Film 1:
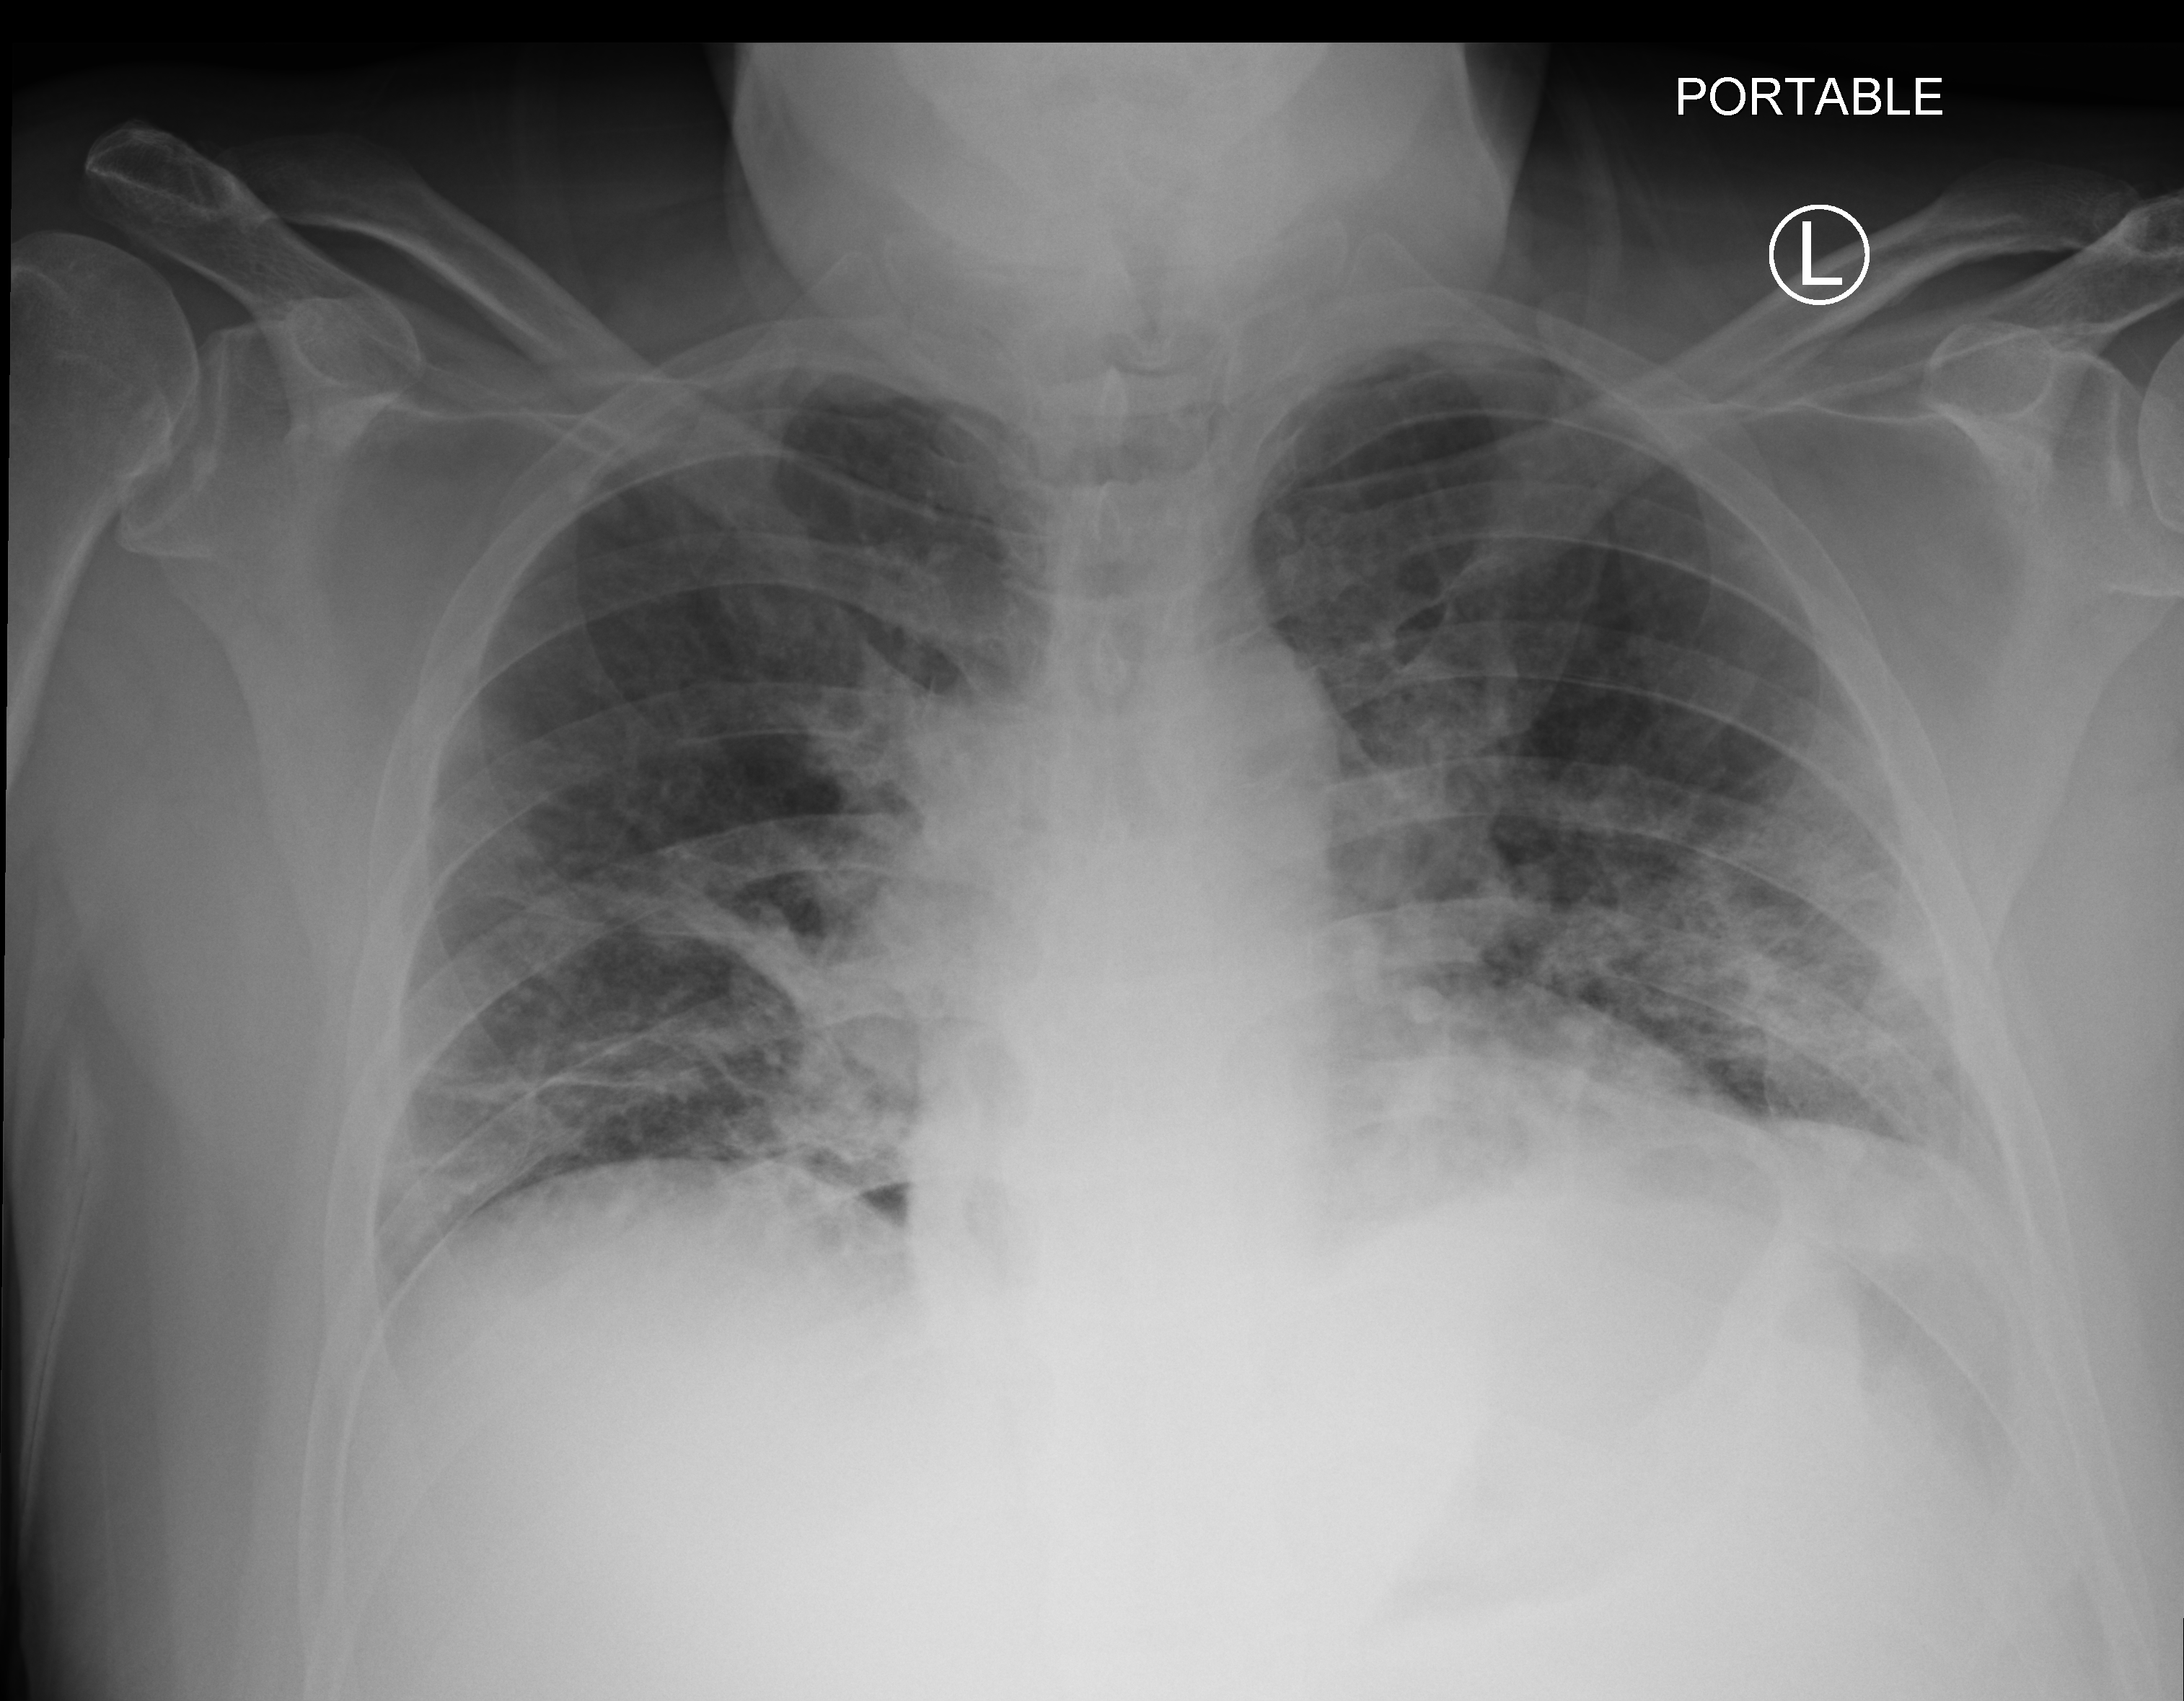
Frontal chest radiograph.
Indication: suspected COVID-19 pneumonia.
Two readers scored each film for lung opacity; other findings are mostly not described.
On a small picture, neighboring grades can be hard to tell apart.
Right lung: one reader saw ground-glass opacity, involving 25–50%; the other saw mixed opacity, mostly ground-glass, involving 51–75%. Left lung: one reader saw mixed opacity, mostly consolidation, involving 25–50%; the other saw mixed opacity, mostly ground-glass, involving 51–75%.
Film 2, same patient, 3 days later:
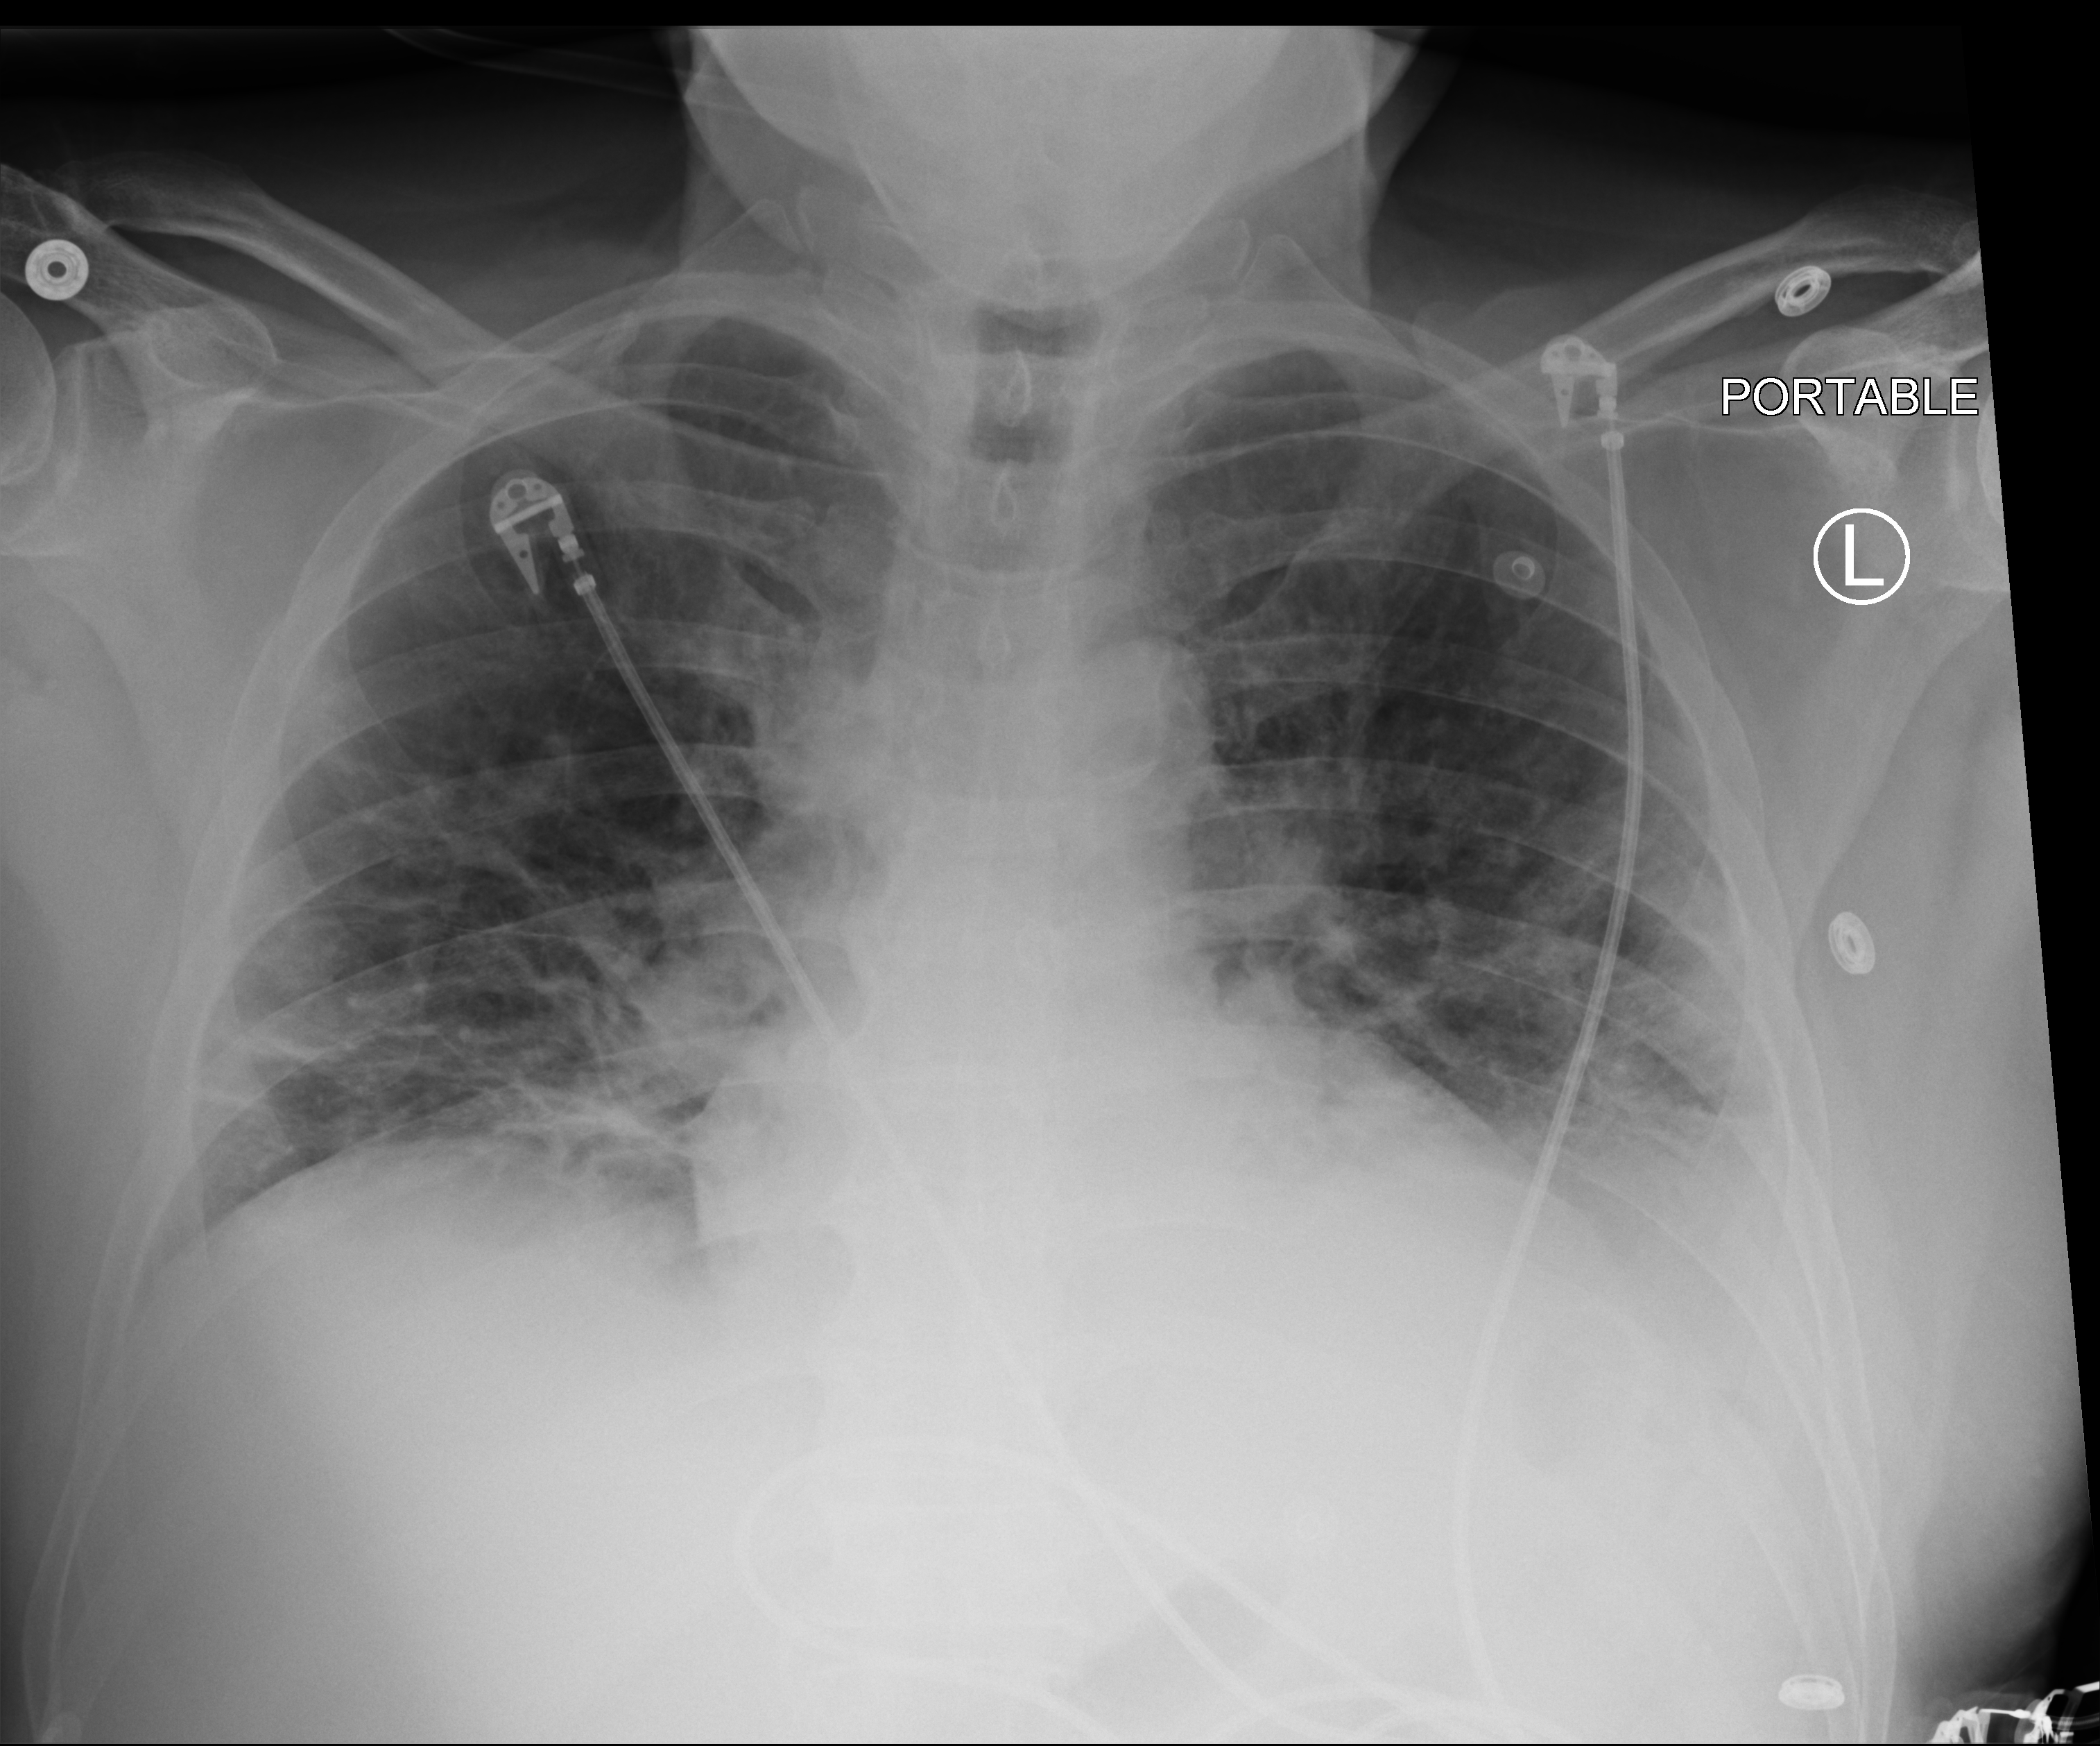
Right lung: mixed opacity, mostly ground-glass, involving 25–75% (readers differ). Left lung: one reader saw mixed opacity, mostly consolidation, involving 25–50%; the other saw mixed opacity, mostly ground-glass, involving 51–75%.
The first and last films have the same mean total extent, 5 of 8.